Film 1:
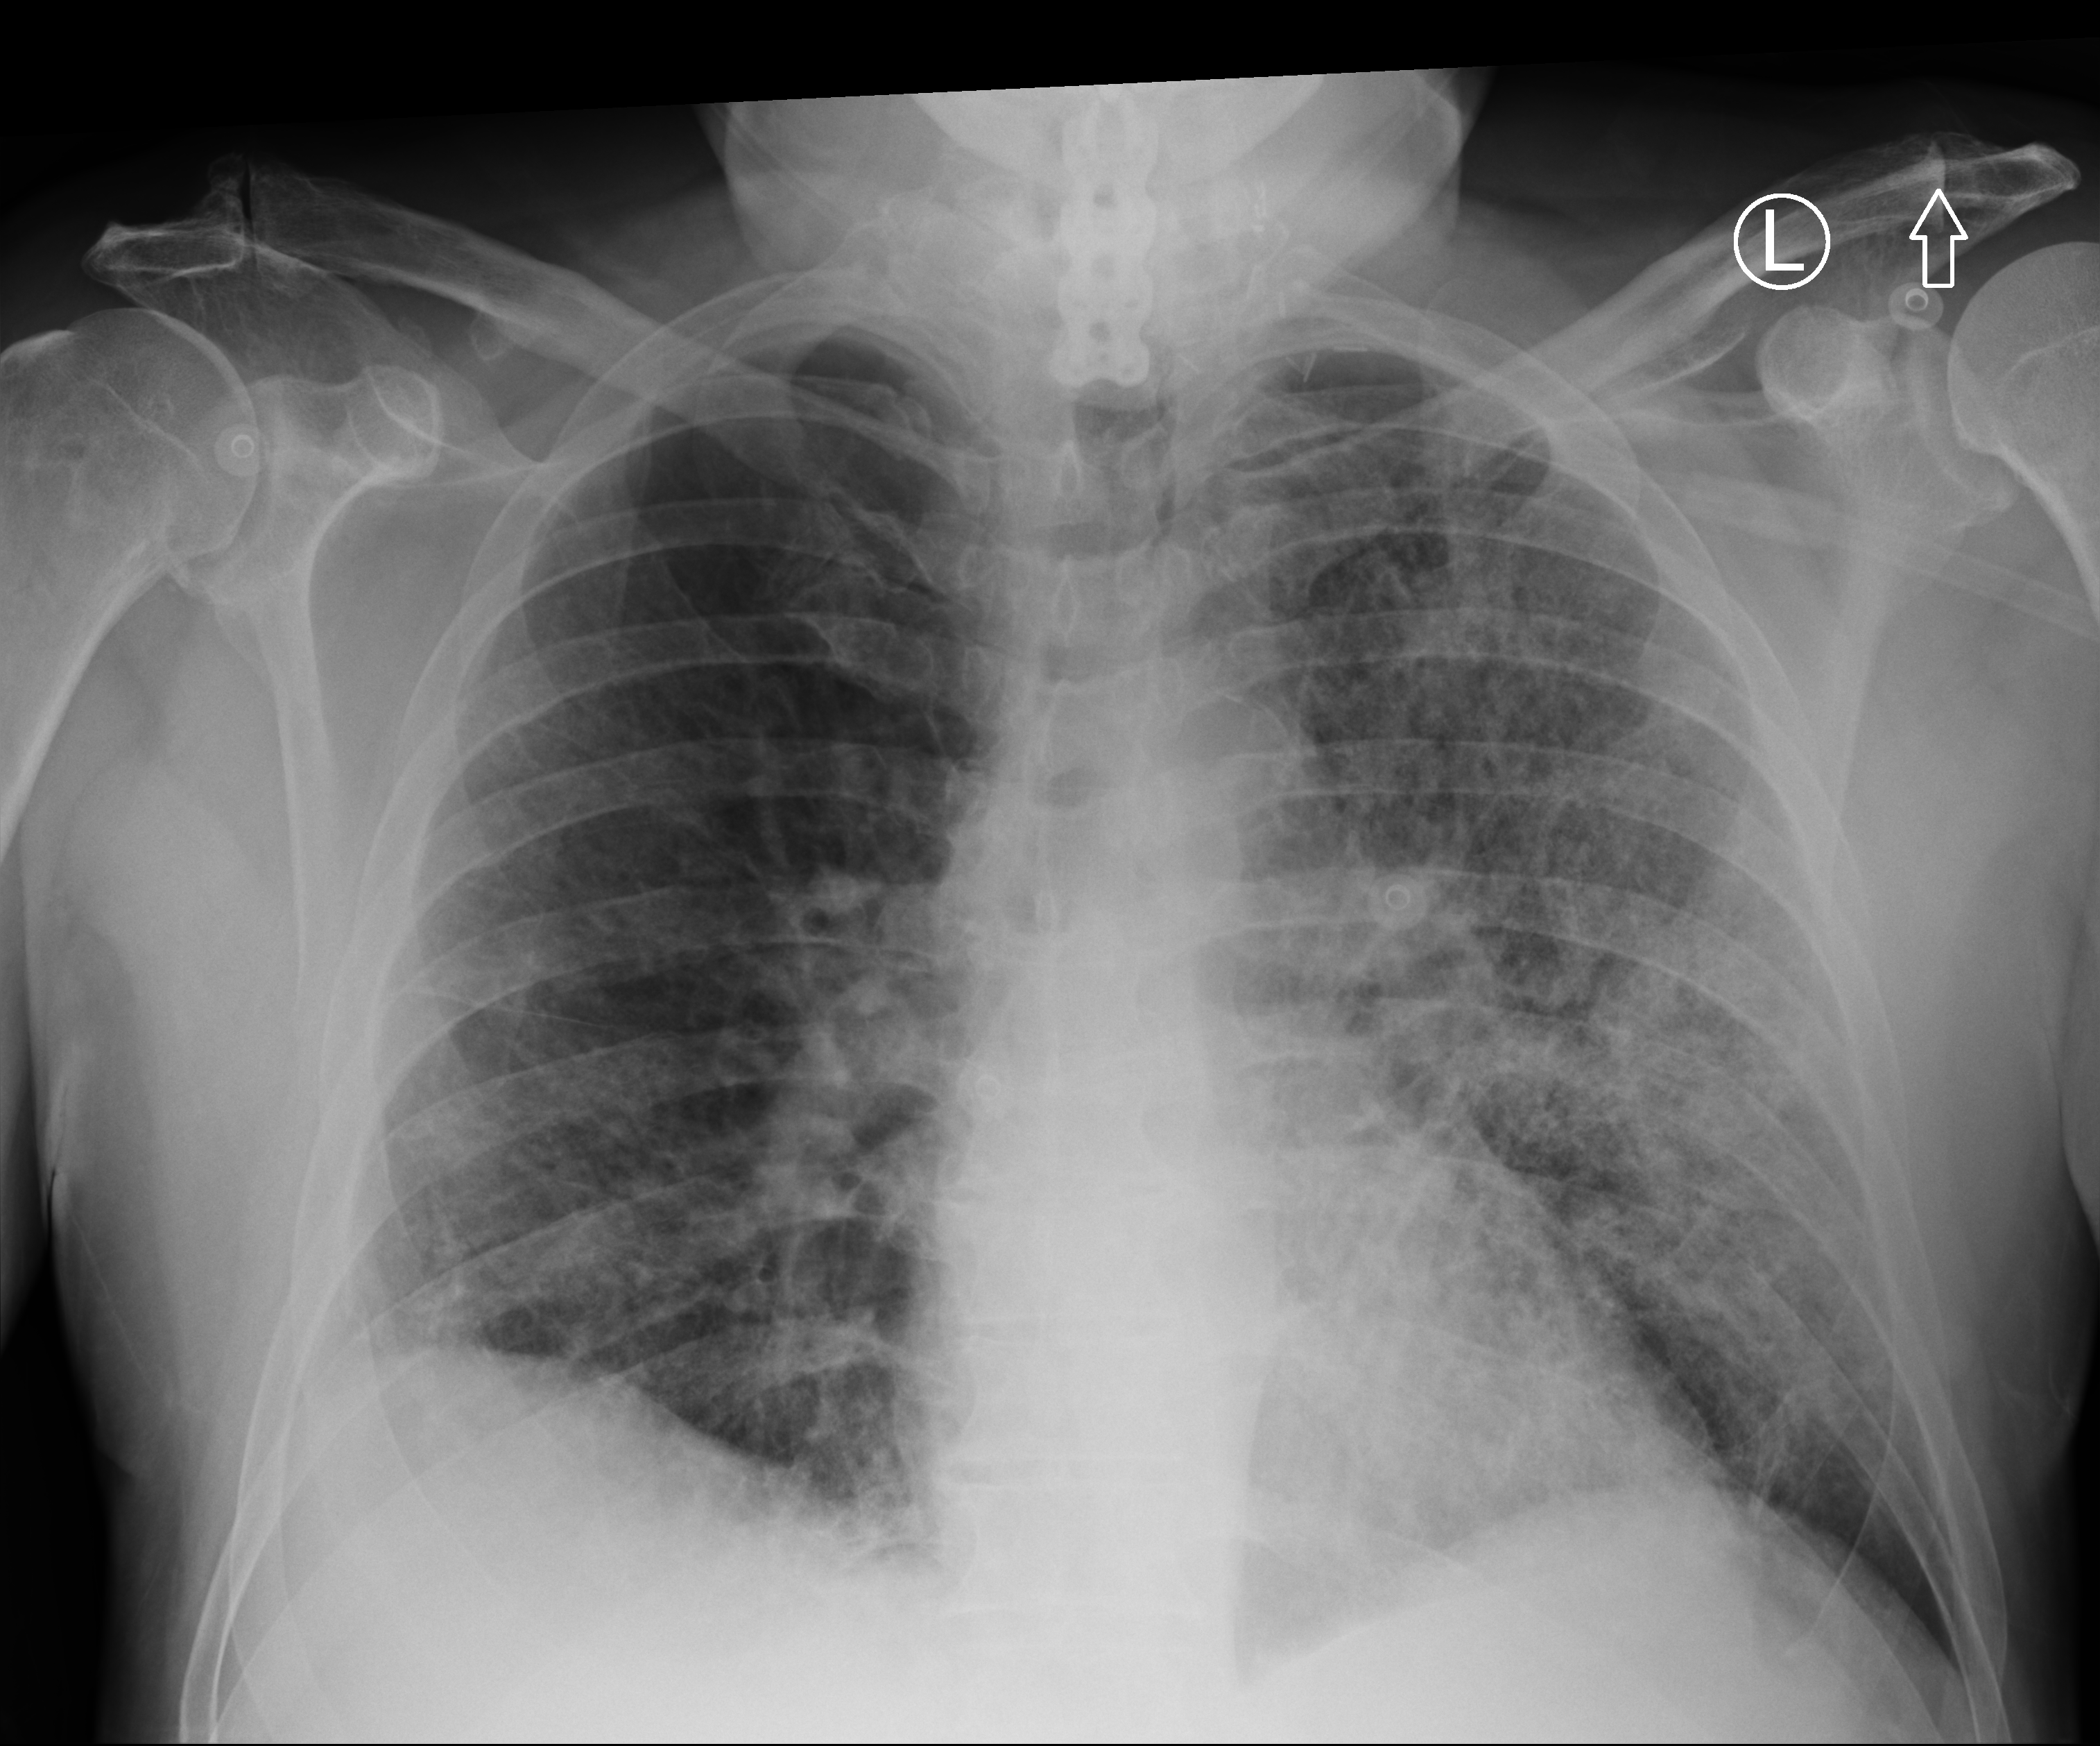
Chest X-ray, frontal view.
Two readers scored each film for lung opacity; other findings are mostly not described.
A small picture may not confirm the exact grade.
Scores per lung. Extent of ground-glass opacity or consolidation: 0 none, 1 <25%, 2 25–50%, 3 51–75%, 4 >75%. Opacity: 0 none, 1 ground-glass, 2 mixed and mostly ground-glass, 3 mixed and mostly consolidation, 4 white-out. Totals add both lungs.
Reader 1: extent right 1, left 4 (total 5); opacity right 1, left 1 (total 2).
Reader 2: extent right 1, left 4 (total 5); opacity right 1, left 2 (total 3).
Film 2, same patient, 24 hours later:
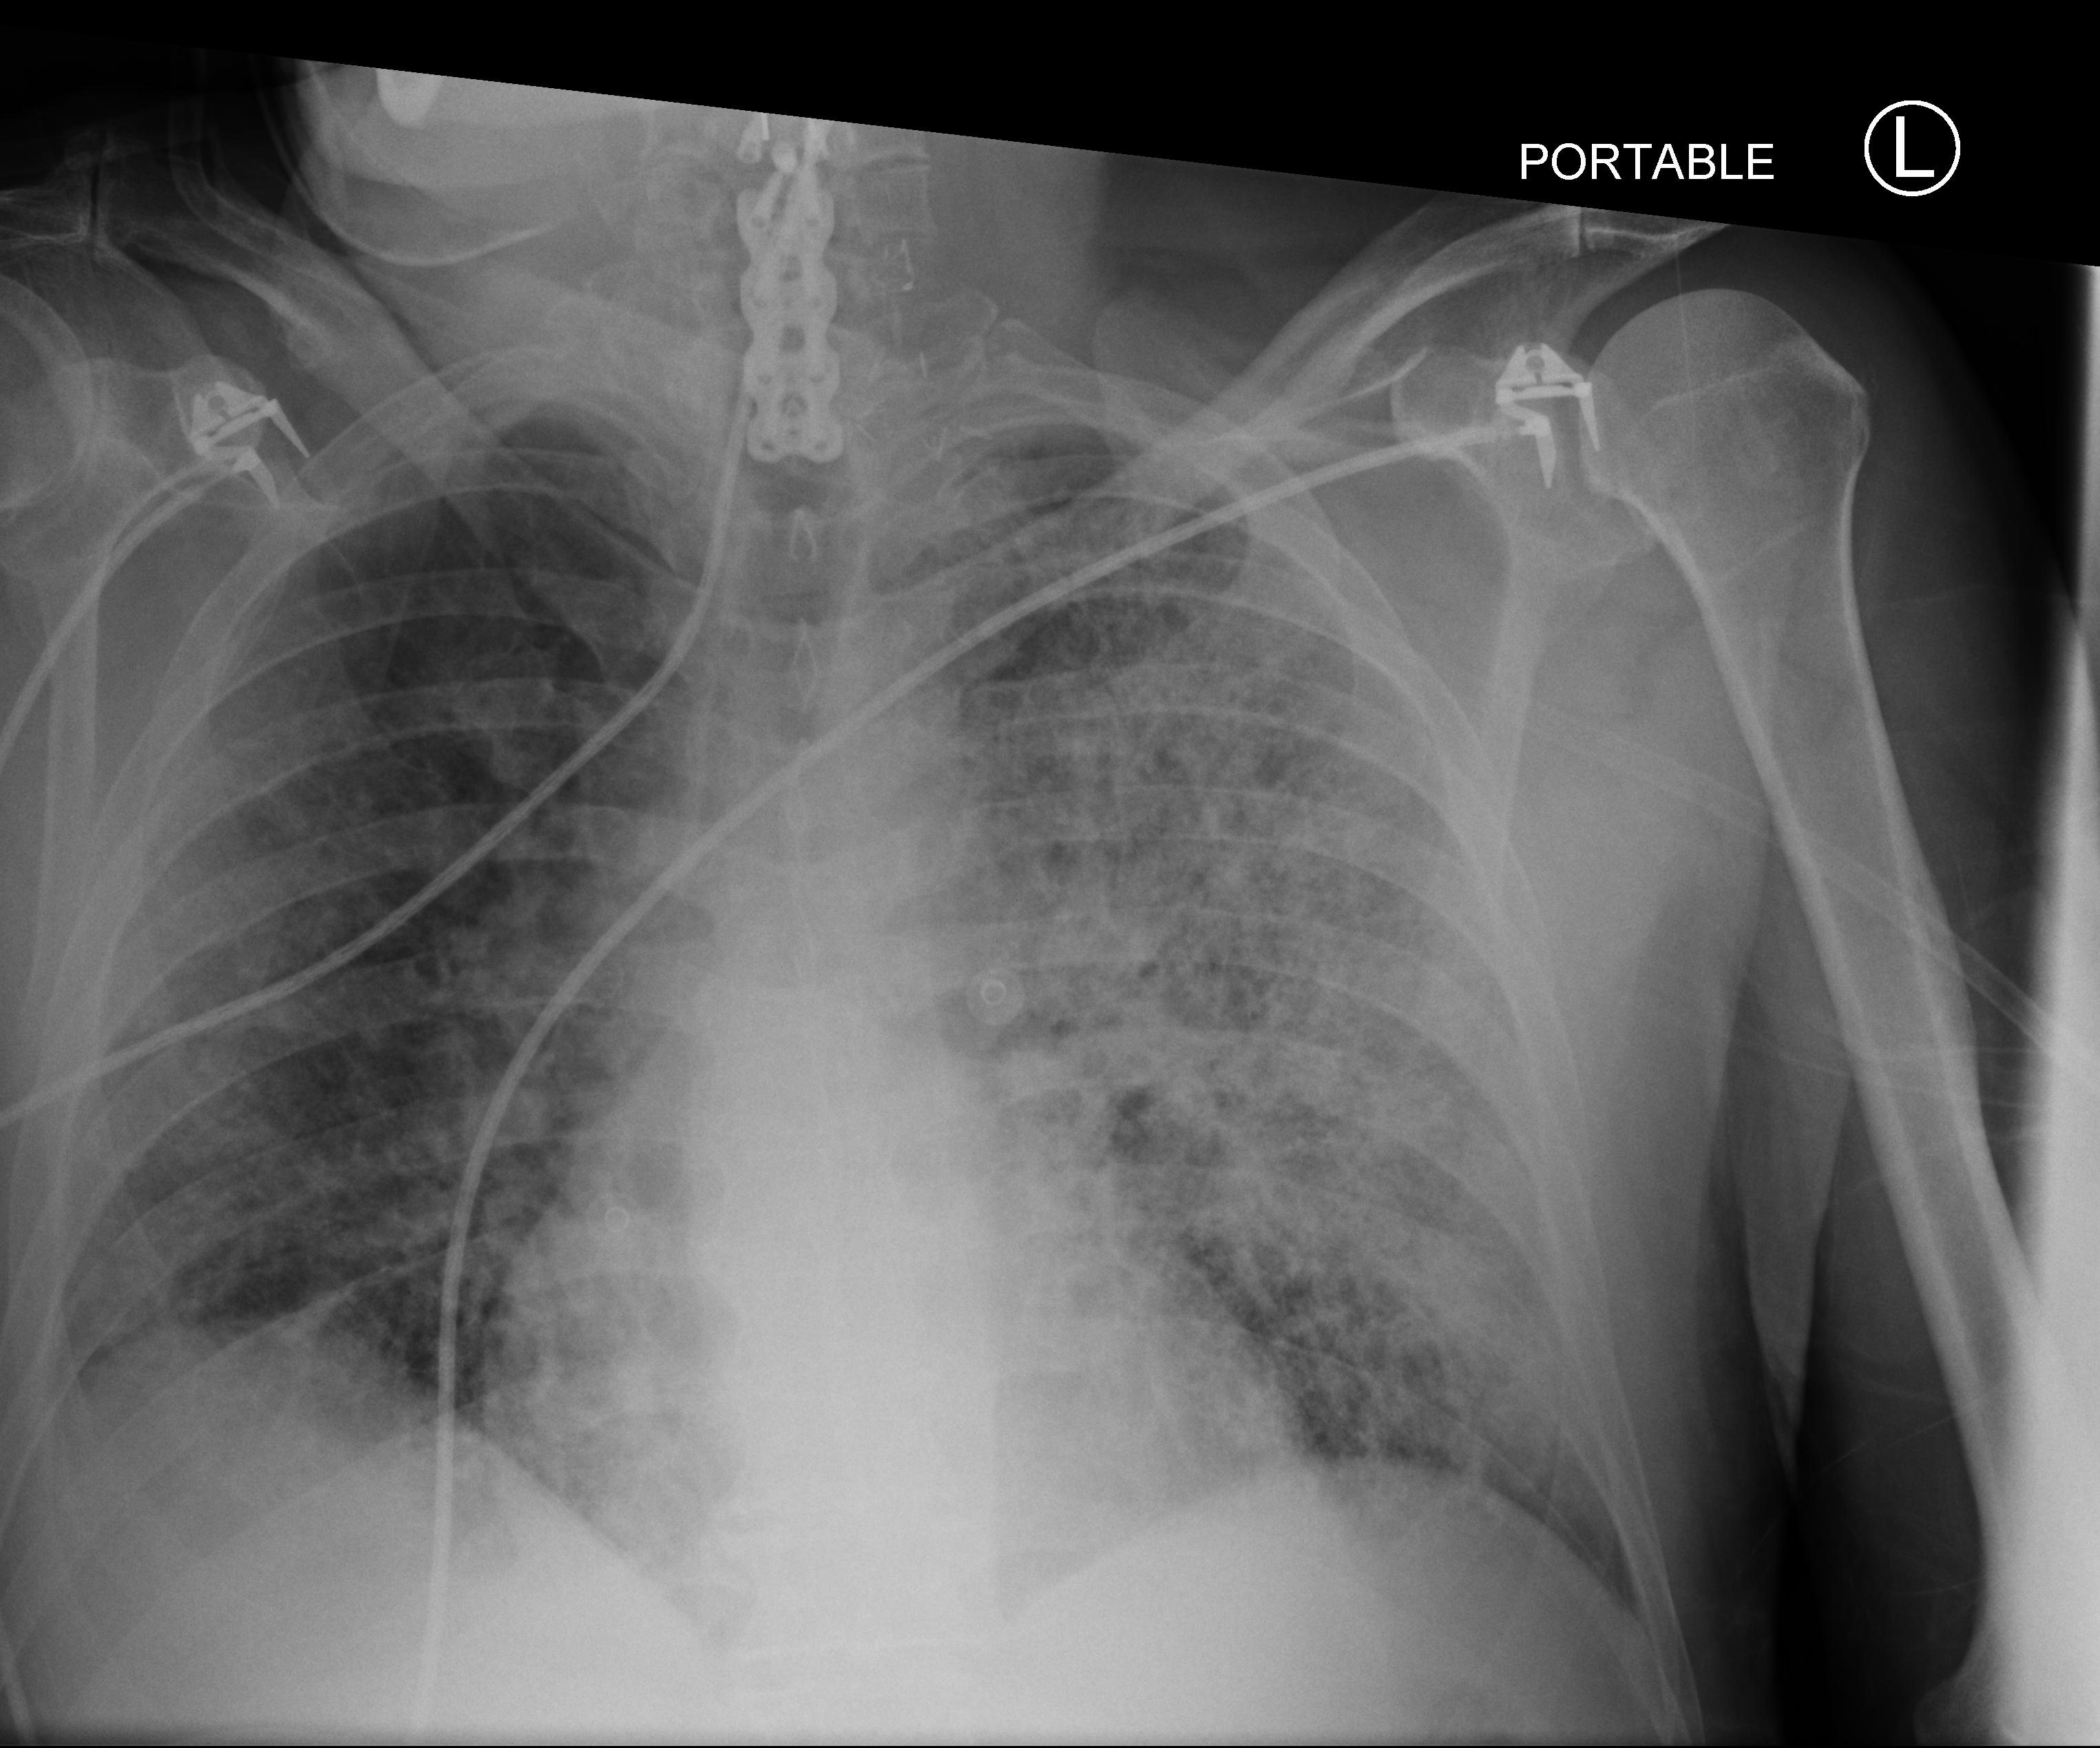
Reader 1: extent right 3, left 4 (total 7); opacity right 1, left 3 (total 4).
Reader 2: extent right 3, left 4 (total 7); opacity right 1, left 3 (total 4).
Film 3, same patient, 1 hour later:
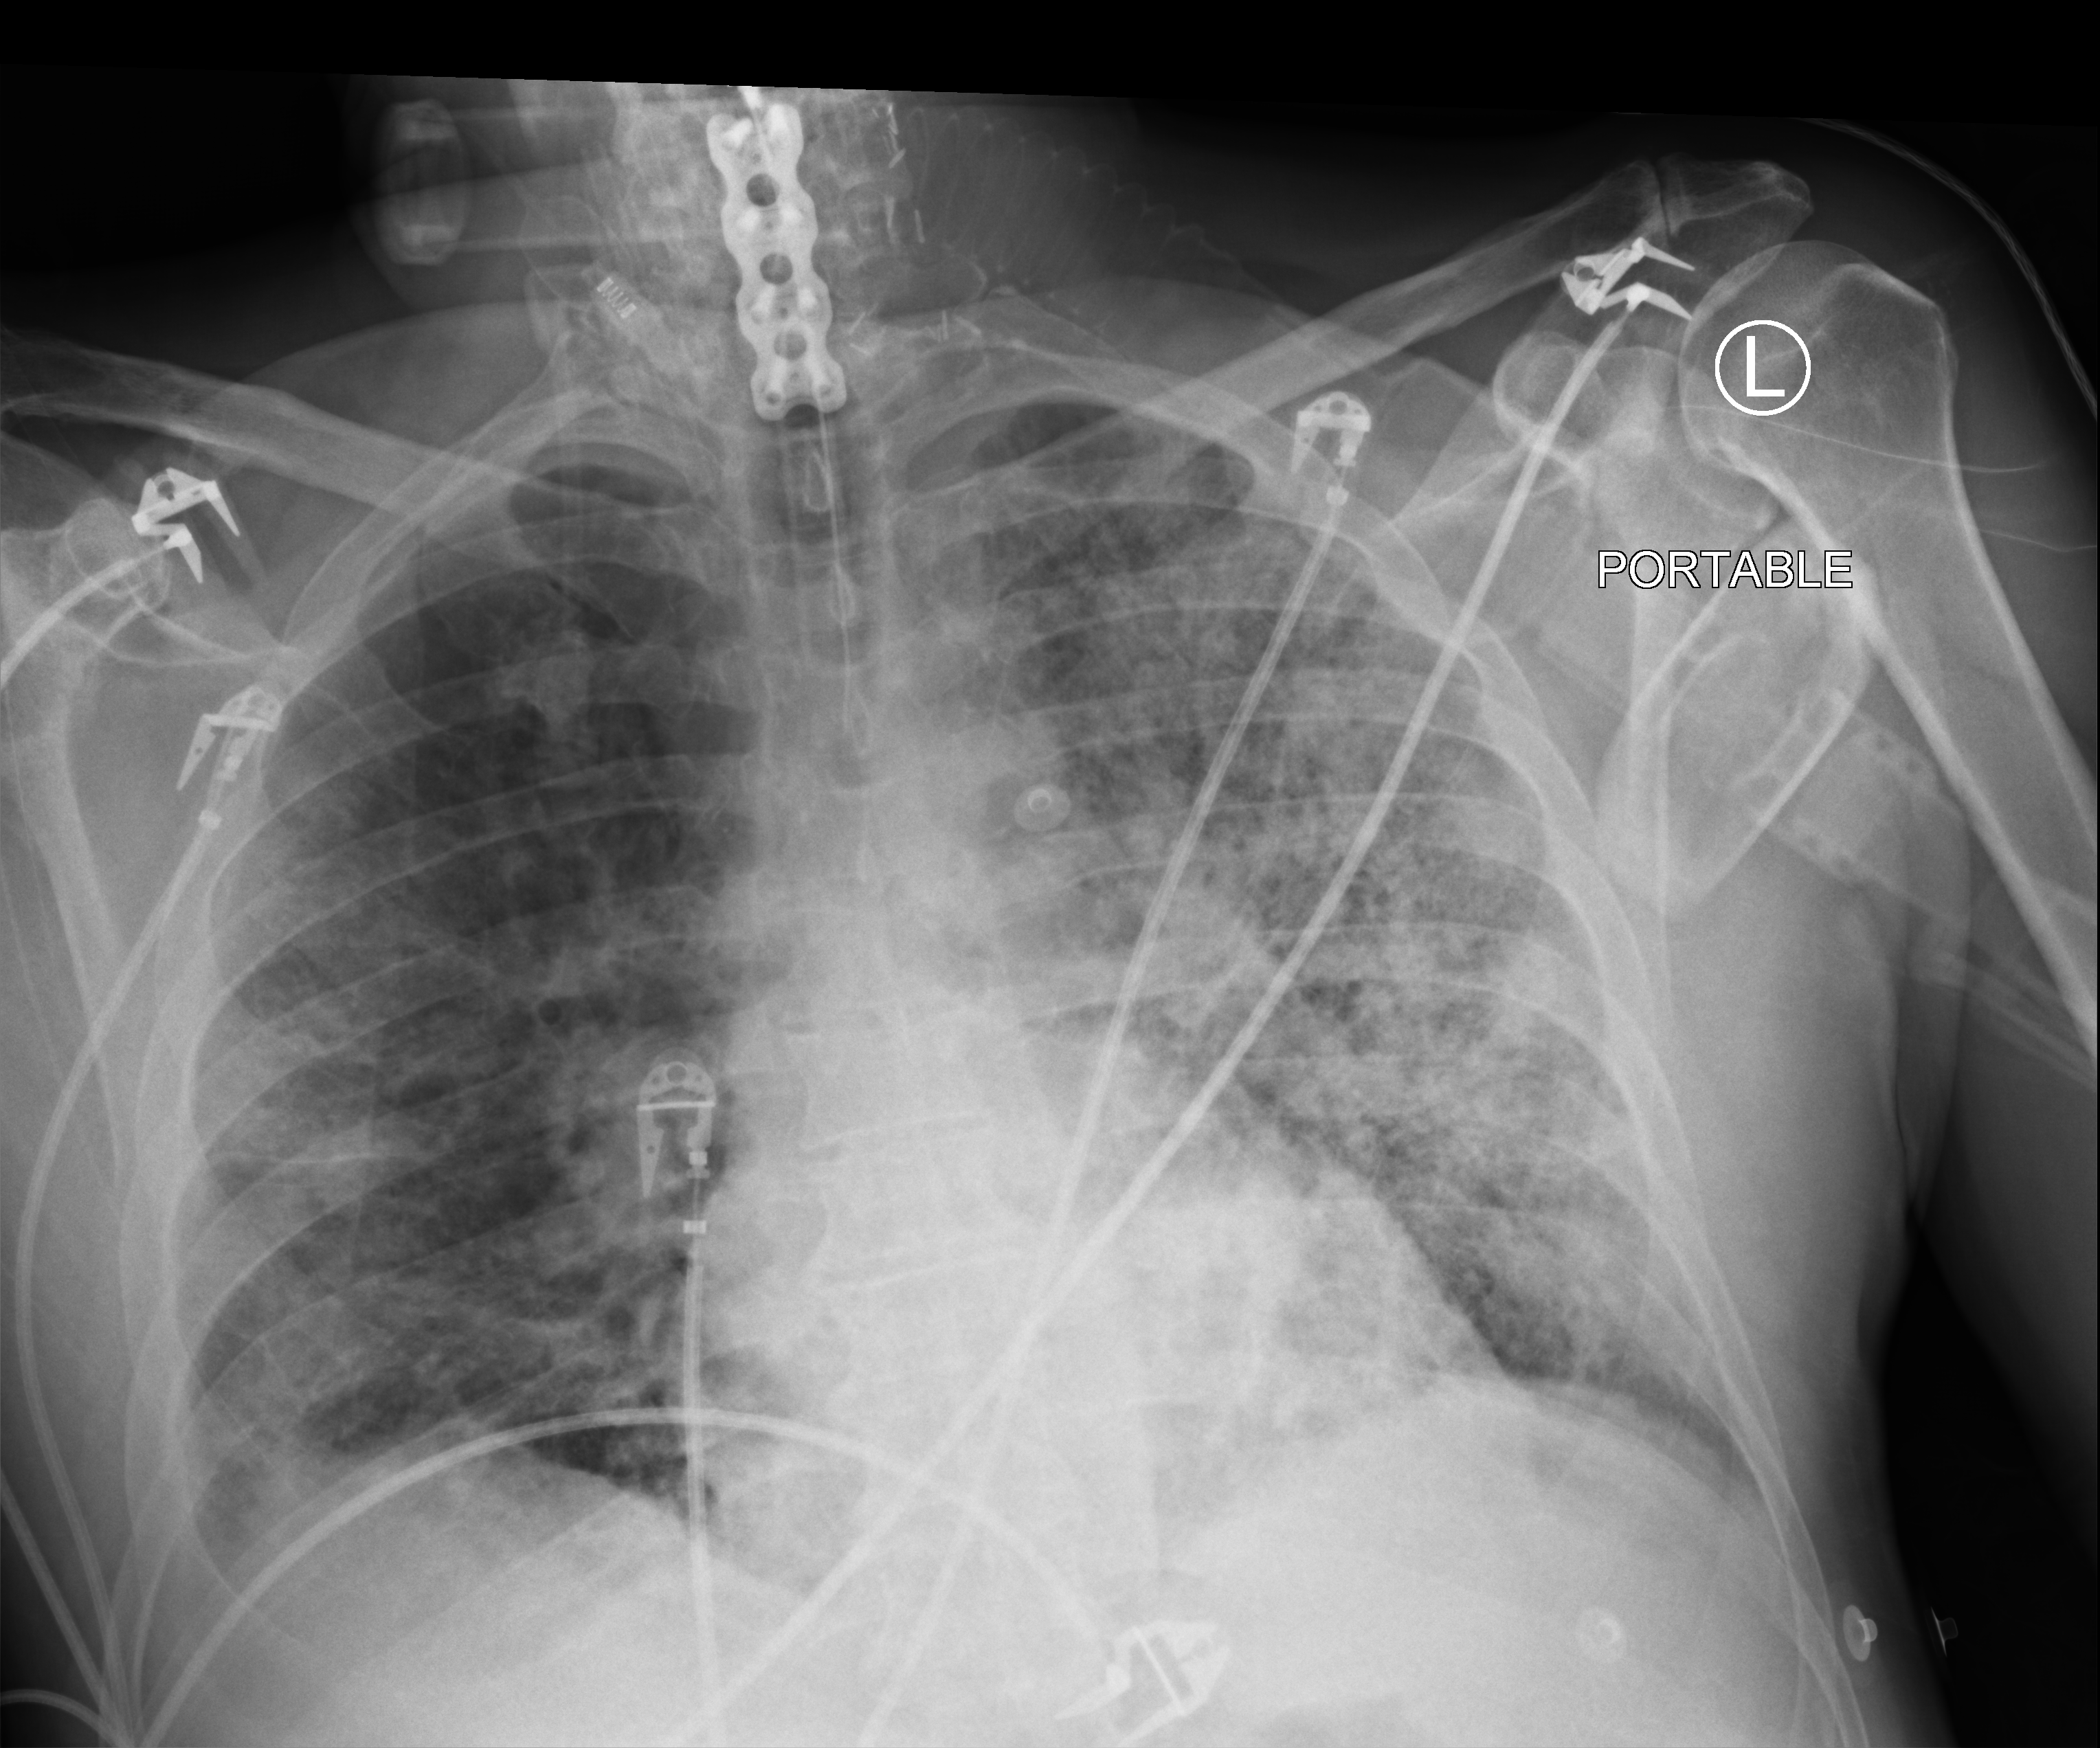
Reader 1: extent right 3, left 4 (total 7); opacity right 1, left 3 (total 4).
Reader 2: extent right 3, left 4 (total 7); opacity right 2, left 3 (total 5).
From the first film to the last, mean total extent rose from 5 to 7 of 8.